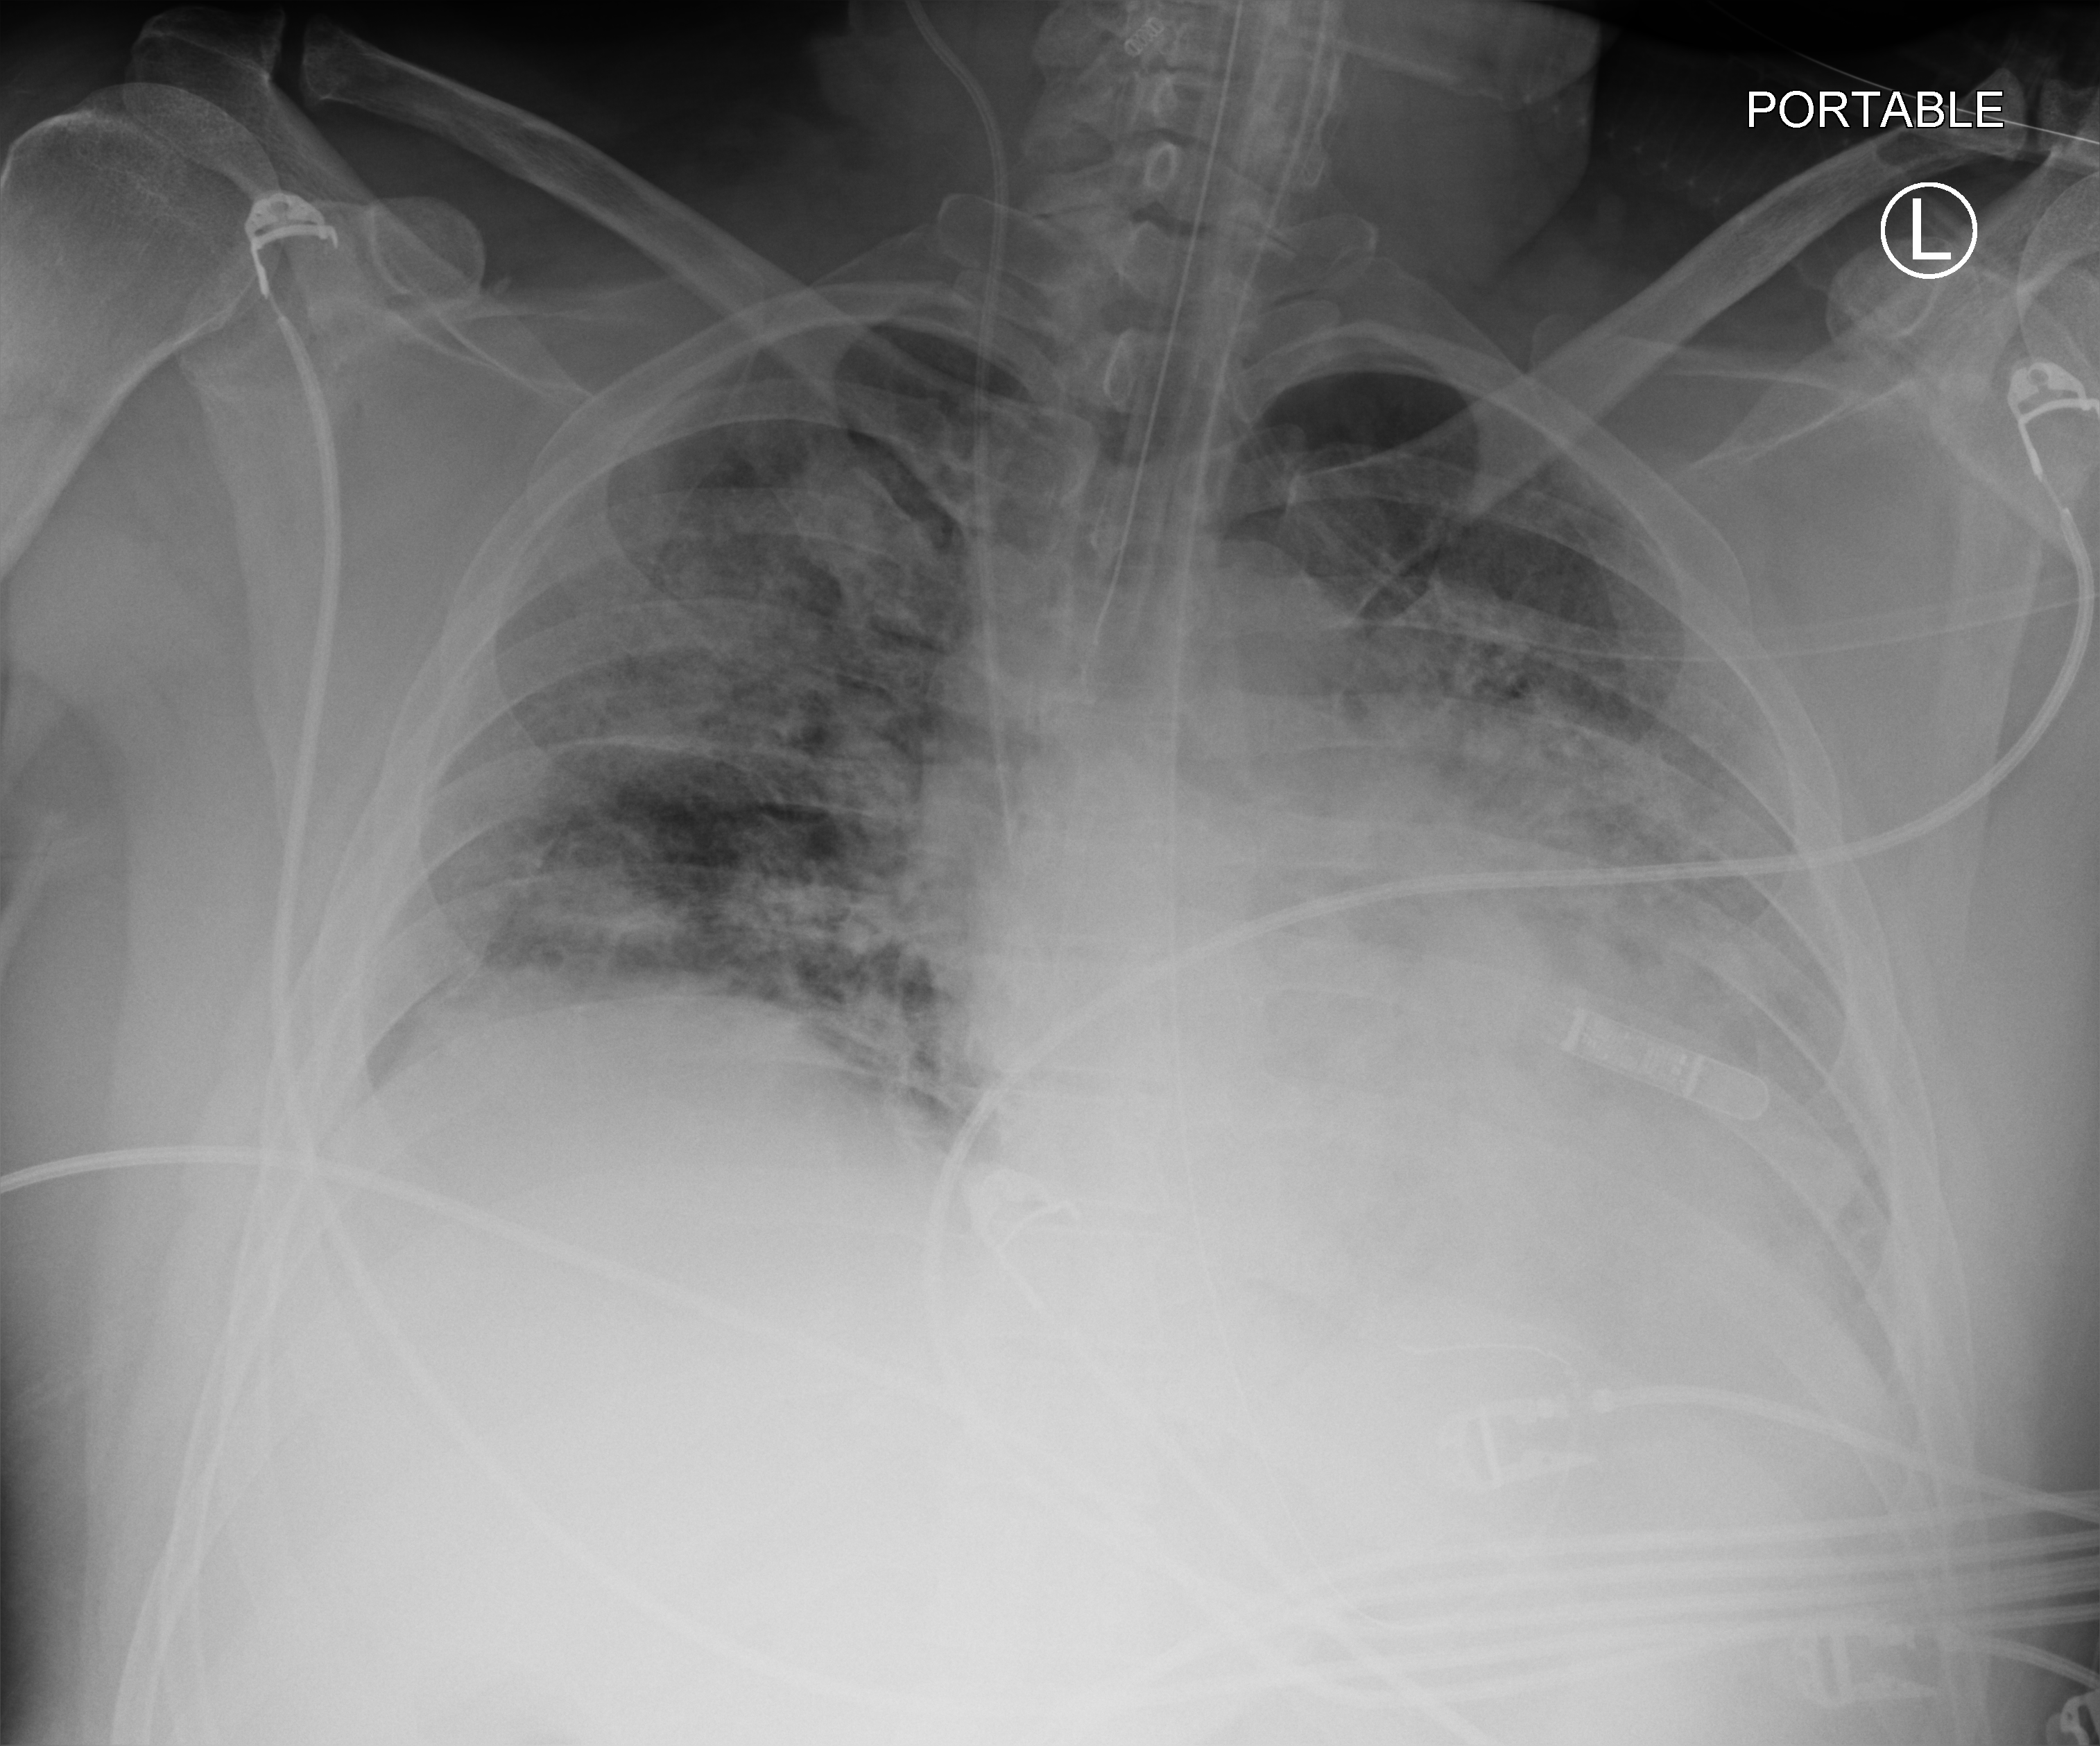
Chest X-ray, frontal view.
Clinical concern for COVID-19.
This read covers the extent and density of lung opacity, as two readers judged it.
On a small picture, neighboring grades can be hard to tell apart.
Right lung: one reader saw ground-glass opacity, involving over 75%; the other saw mixed opacity, mostly ground-glass, involving over 75%. Left lung: mixed opacity, mostly consolidation, involving over 75%.